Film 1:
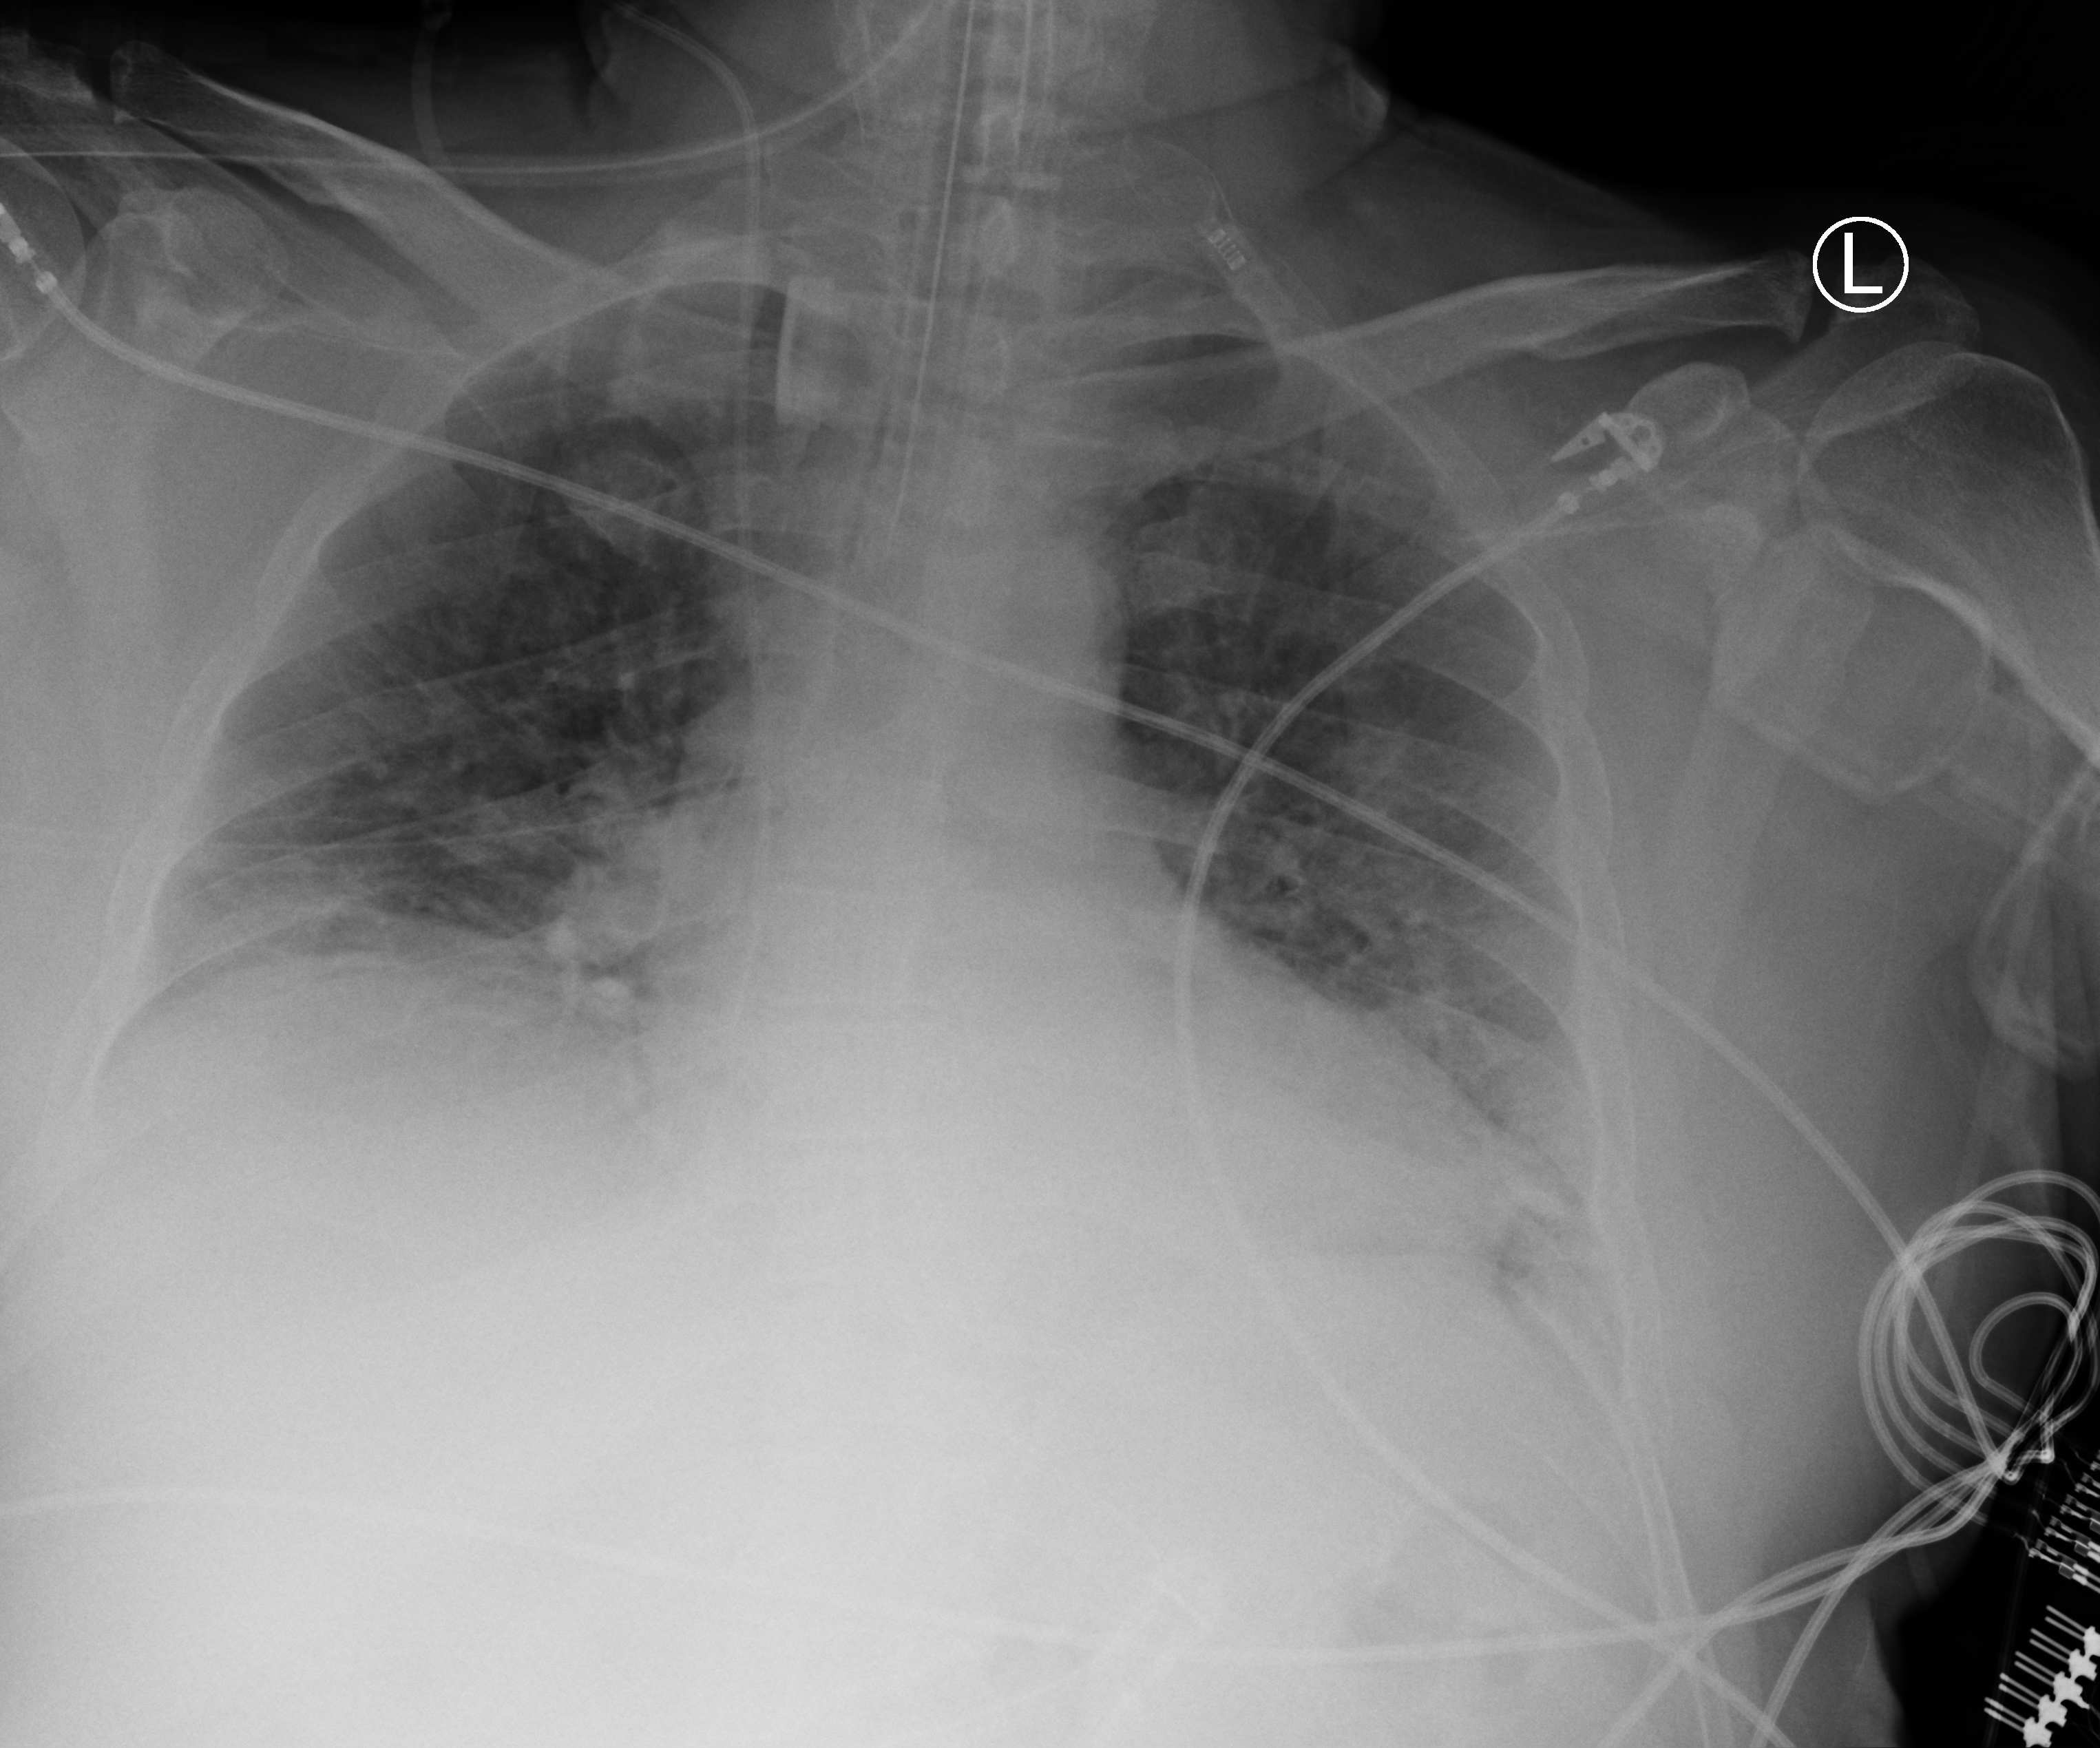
Chest X-ray, frontal view.
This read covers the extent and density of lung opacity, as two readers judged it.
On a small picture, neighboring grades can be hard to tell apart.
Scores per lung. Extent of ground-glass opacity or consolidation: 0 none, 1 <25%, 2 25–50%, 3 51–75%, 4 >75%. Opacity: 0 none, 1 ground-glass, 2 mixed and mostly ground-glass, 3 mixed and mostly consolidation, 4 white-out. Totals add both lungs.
{"reads": [{"right_extent": 1, "right_opacity": 1, "left_extent": 1, "left_opacity": 1}, {"right_extent": 2, "right_opacity": 1, "left_extent": 2, "left_opacity": 2}]}
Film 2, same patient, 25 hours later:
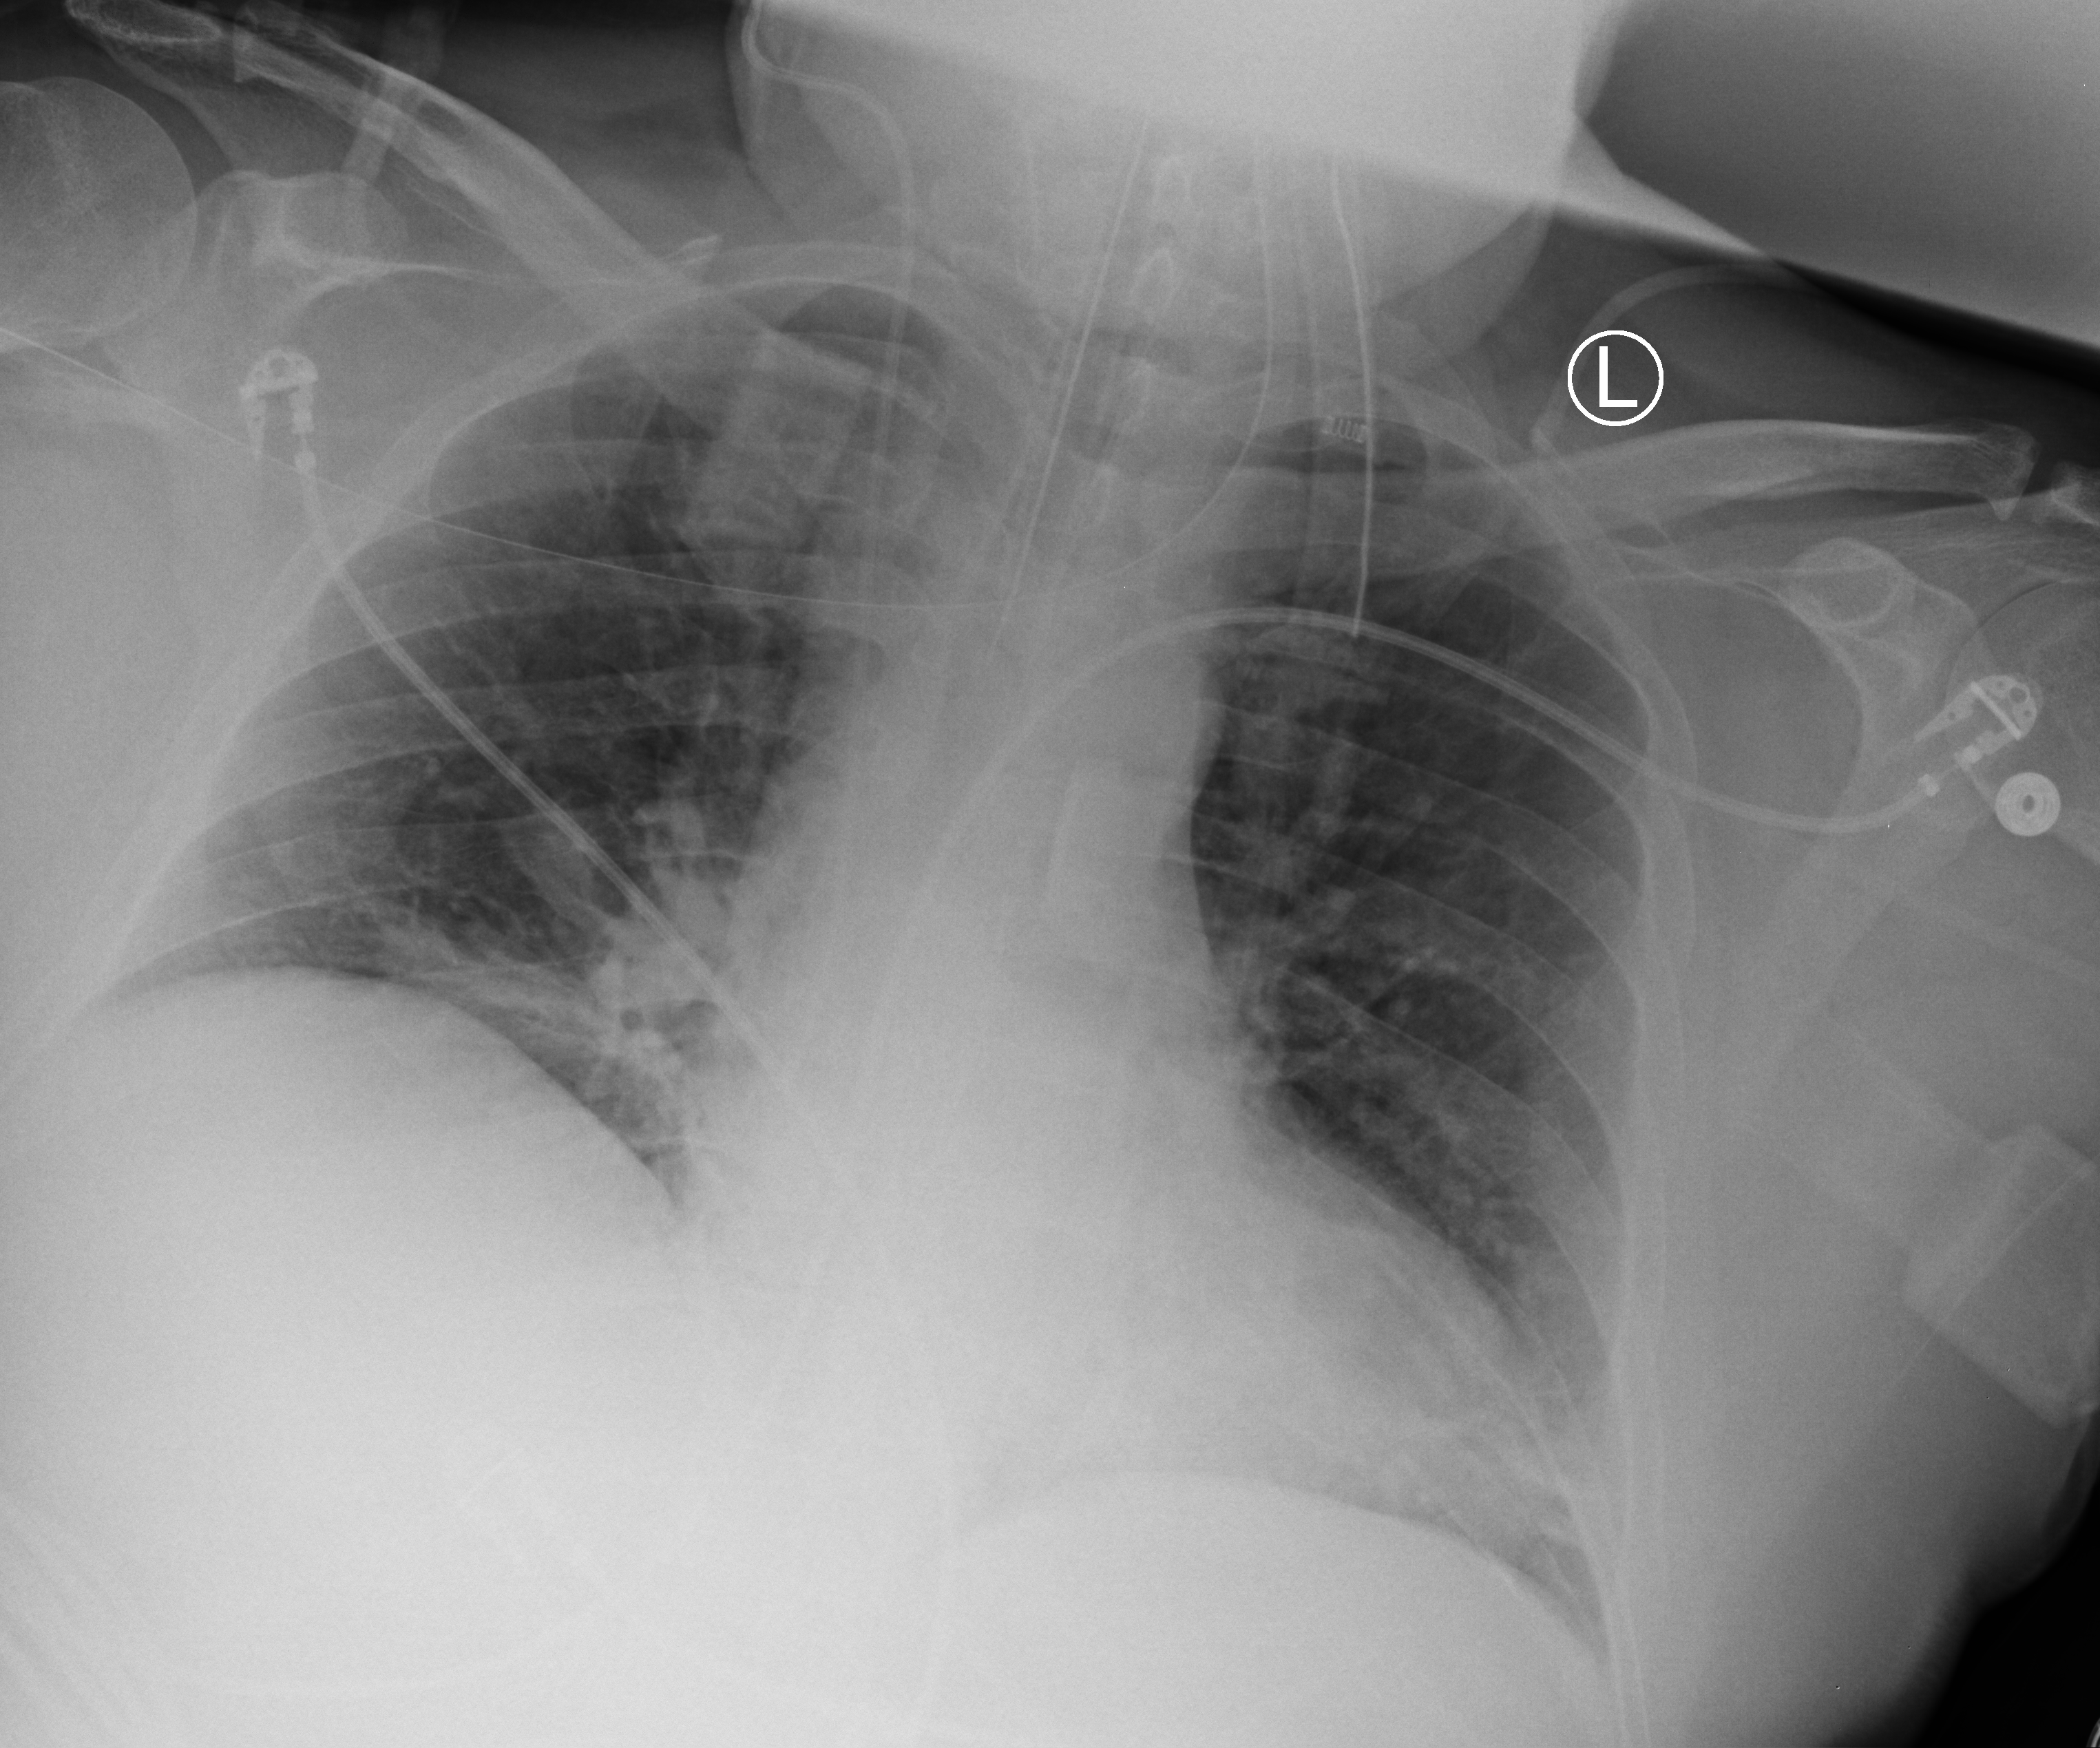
{"reads": [{"right_extent": 1, "right_opacity": 1, "left_extent": 1, "left_opacity": 1}, {"right_extent": 1, "right_opacity": 1, "left_extent": 1, "left_opacity": 1}]}
Mean total extent fell from 3 of 8 on the first film to 2 on the last.